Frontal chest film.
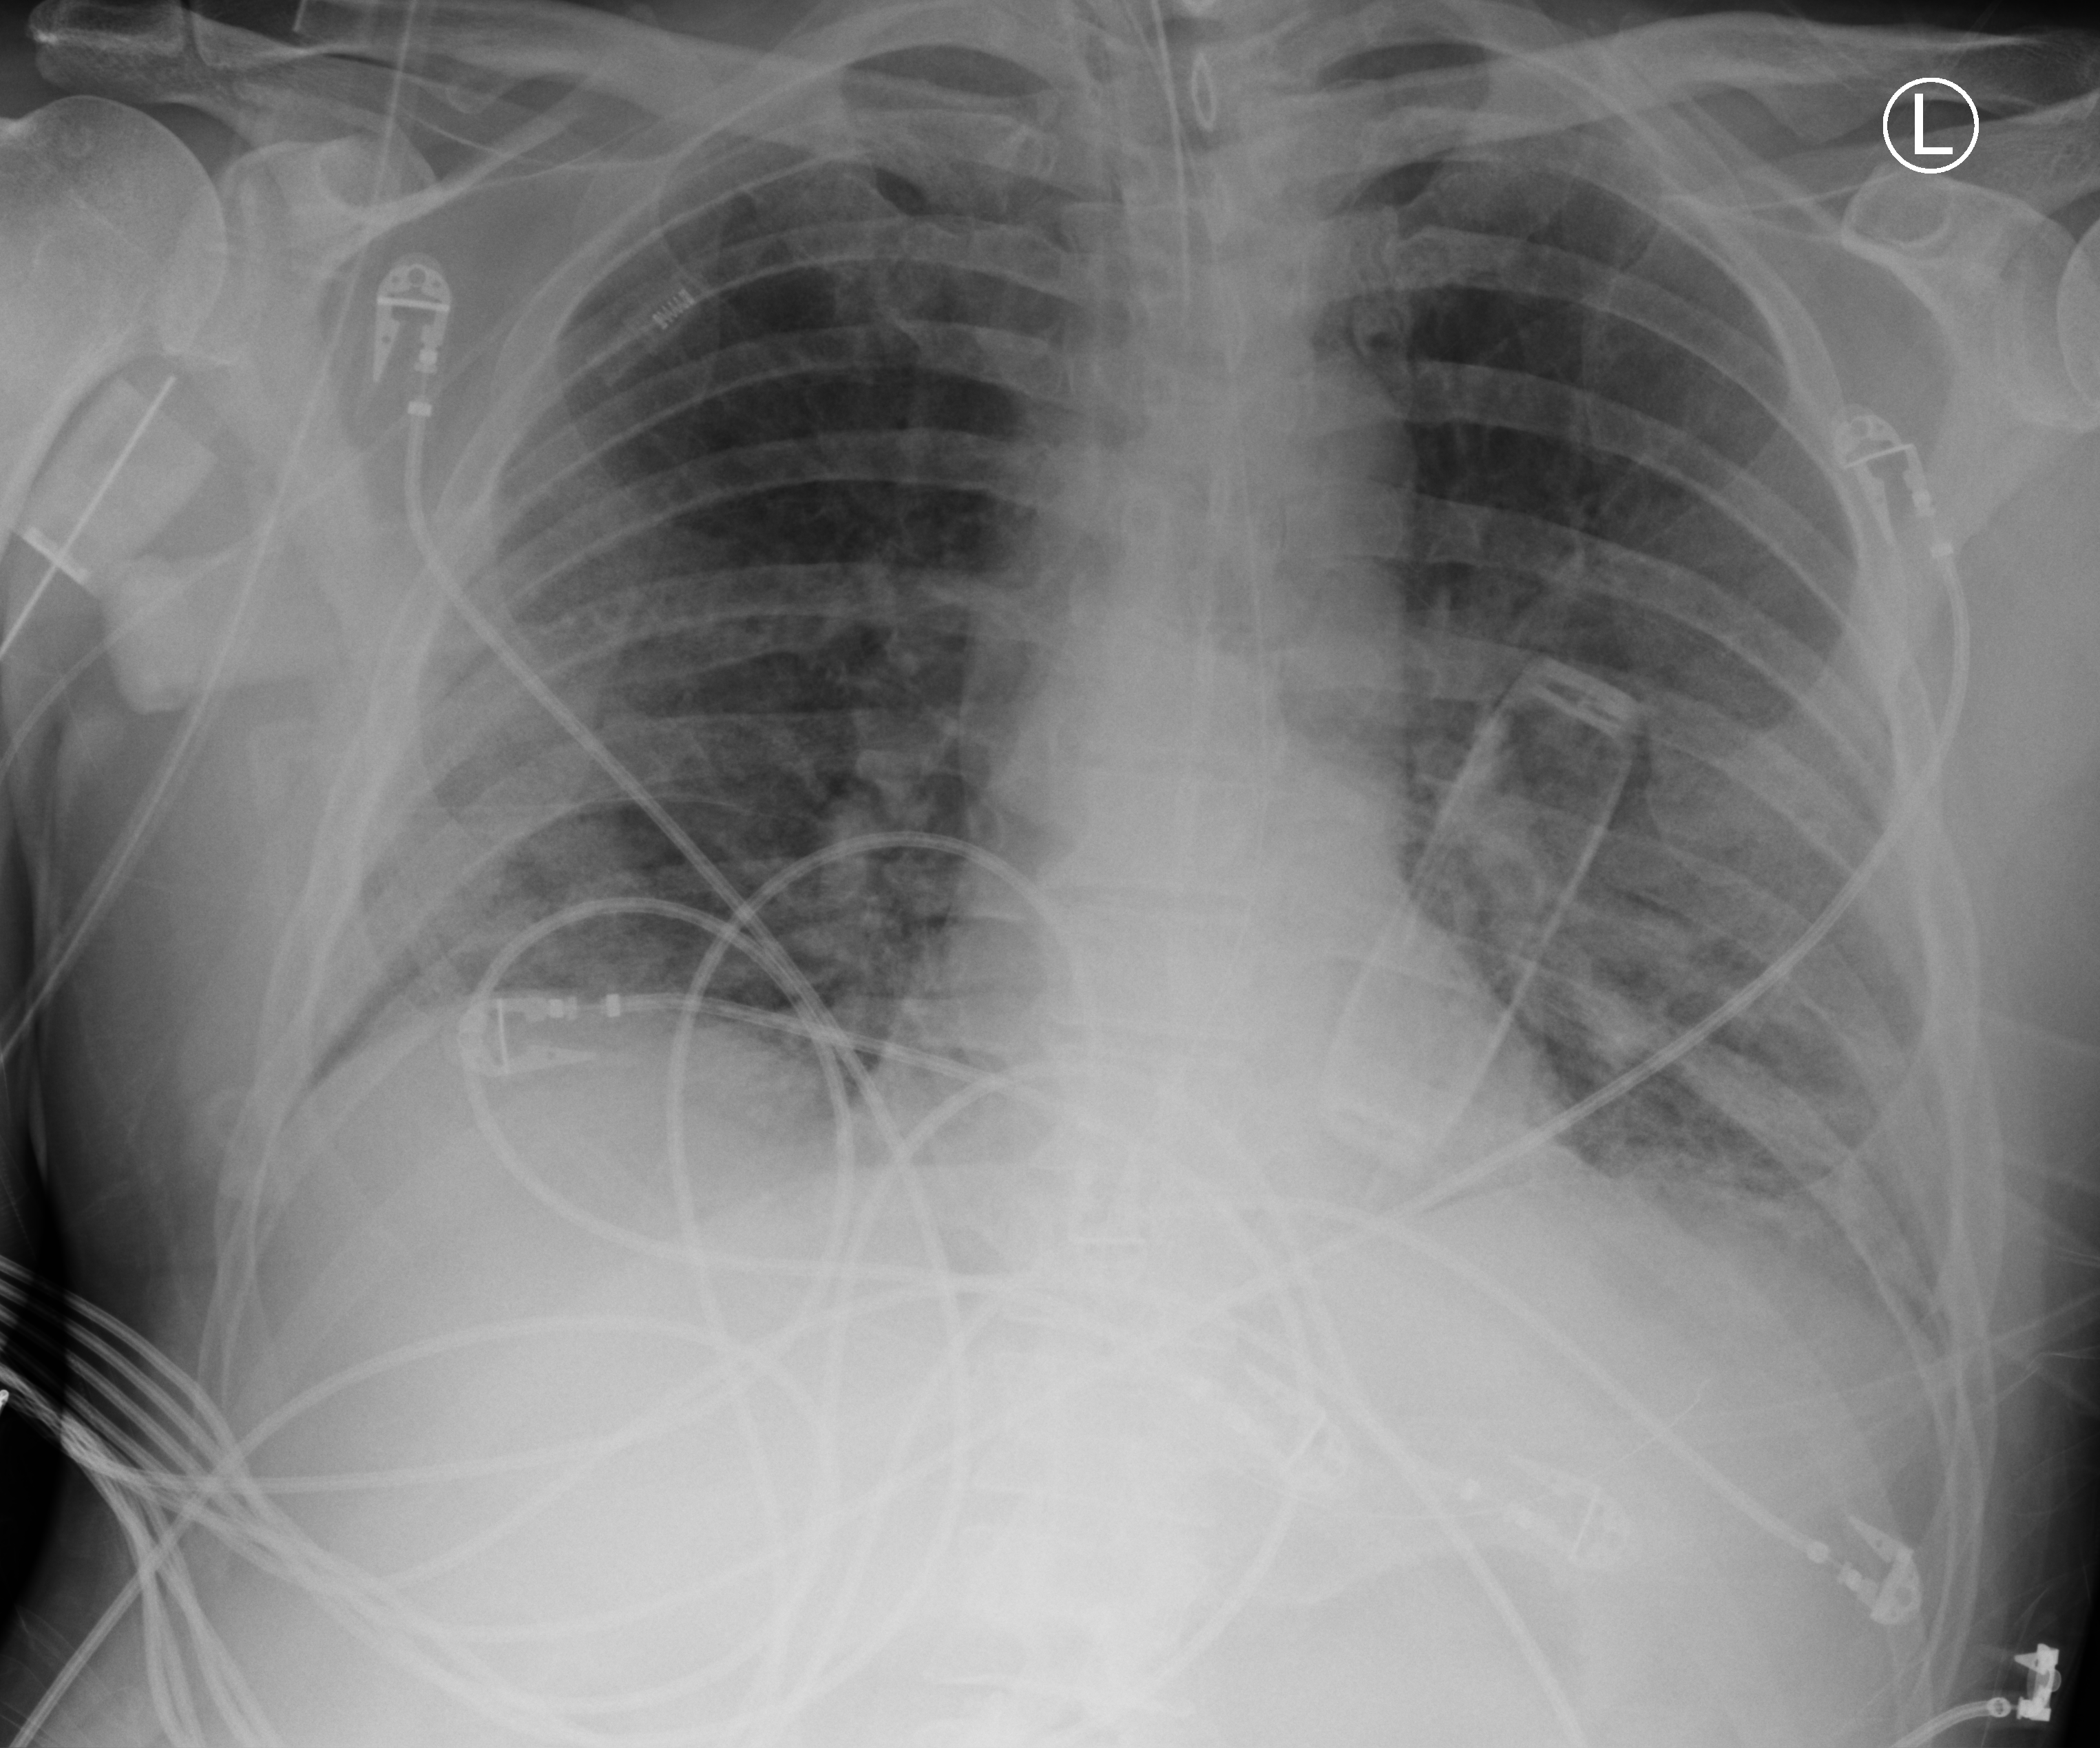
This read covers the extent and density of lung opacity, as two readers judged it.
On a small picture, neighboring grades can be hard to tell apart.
Right lung: ground-glass opacity, involving 25–50%. Left lung: one reader saw ground-glass opacity, involving 25–50%; the other saw mixed opacity, mostly ground-glass, involving 51–75%.